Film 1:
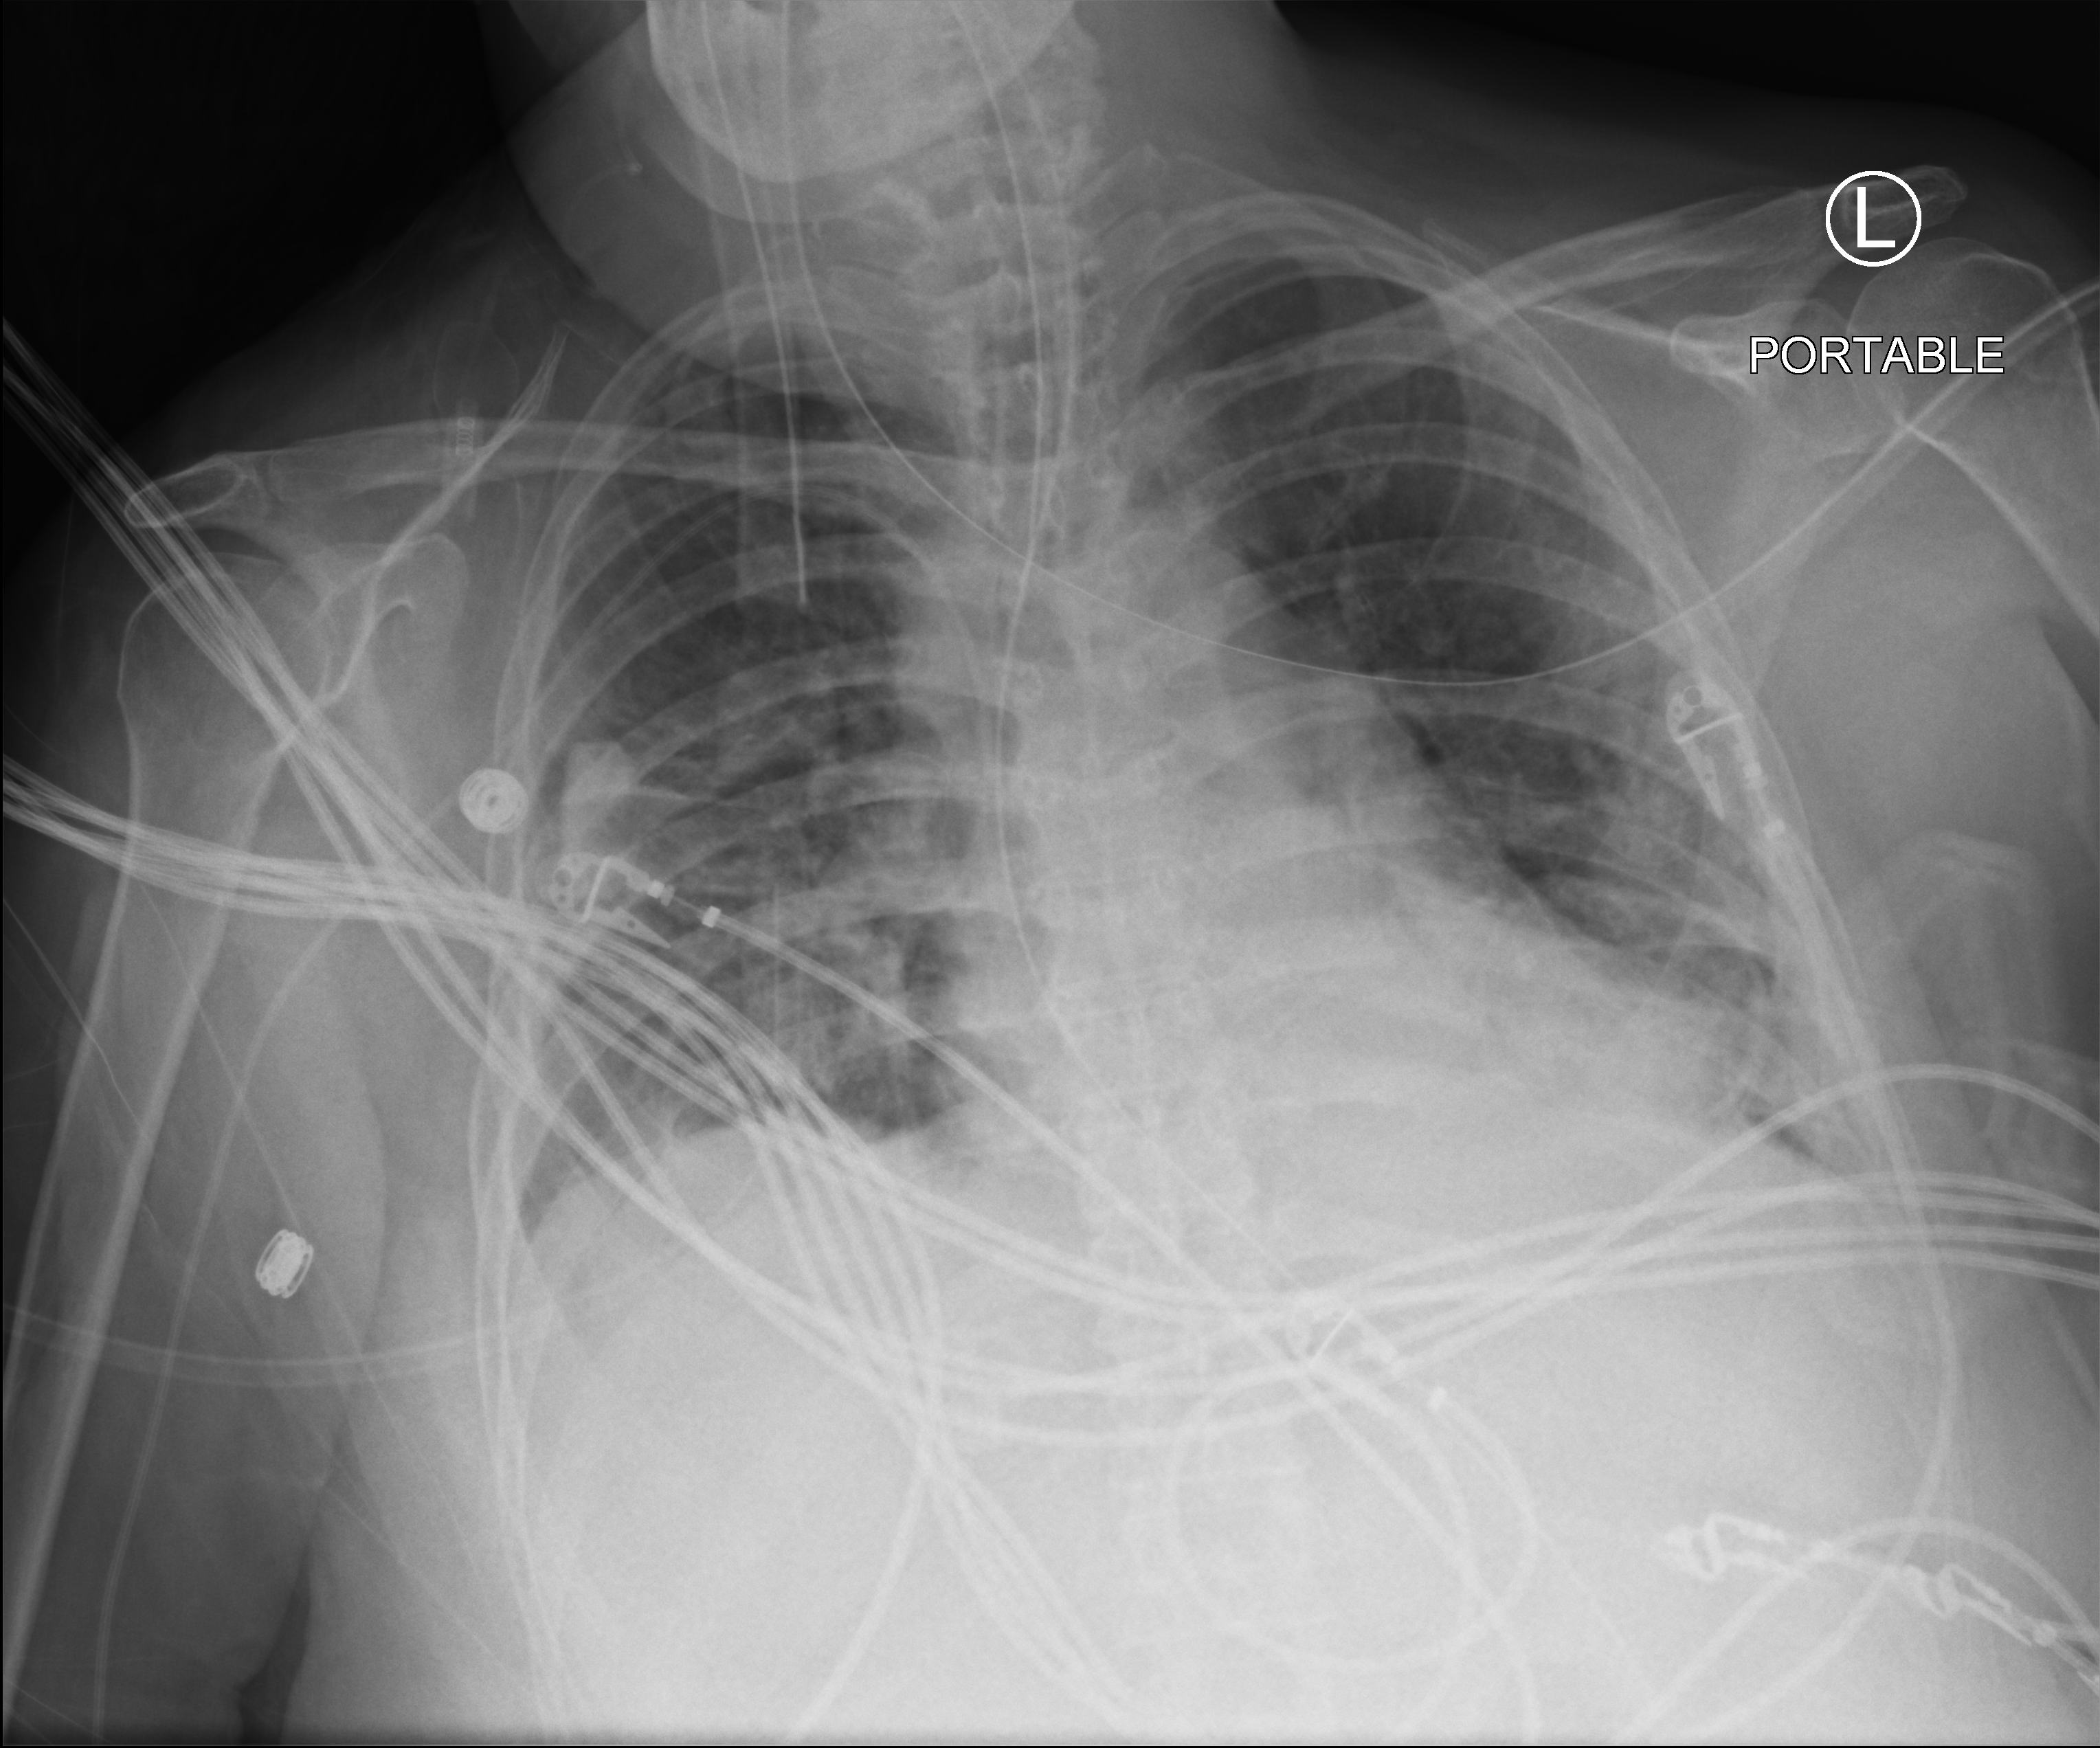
Frontal chest radiograph.
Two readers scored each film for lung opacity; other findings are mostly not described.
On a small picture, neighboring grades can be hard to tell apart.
Right lung: one reader saw ground-glass opacity, involving 25–50%; the other saw mixed opacity, mostly ground-glass, involving 51–75%. Left lung: mixed opacity, mostly ground-glass, involving 25–75% (readers differ).
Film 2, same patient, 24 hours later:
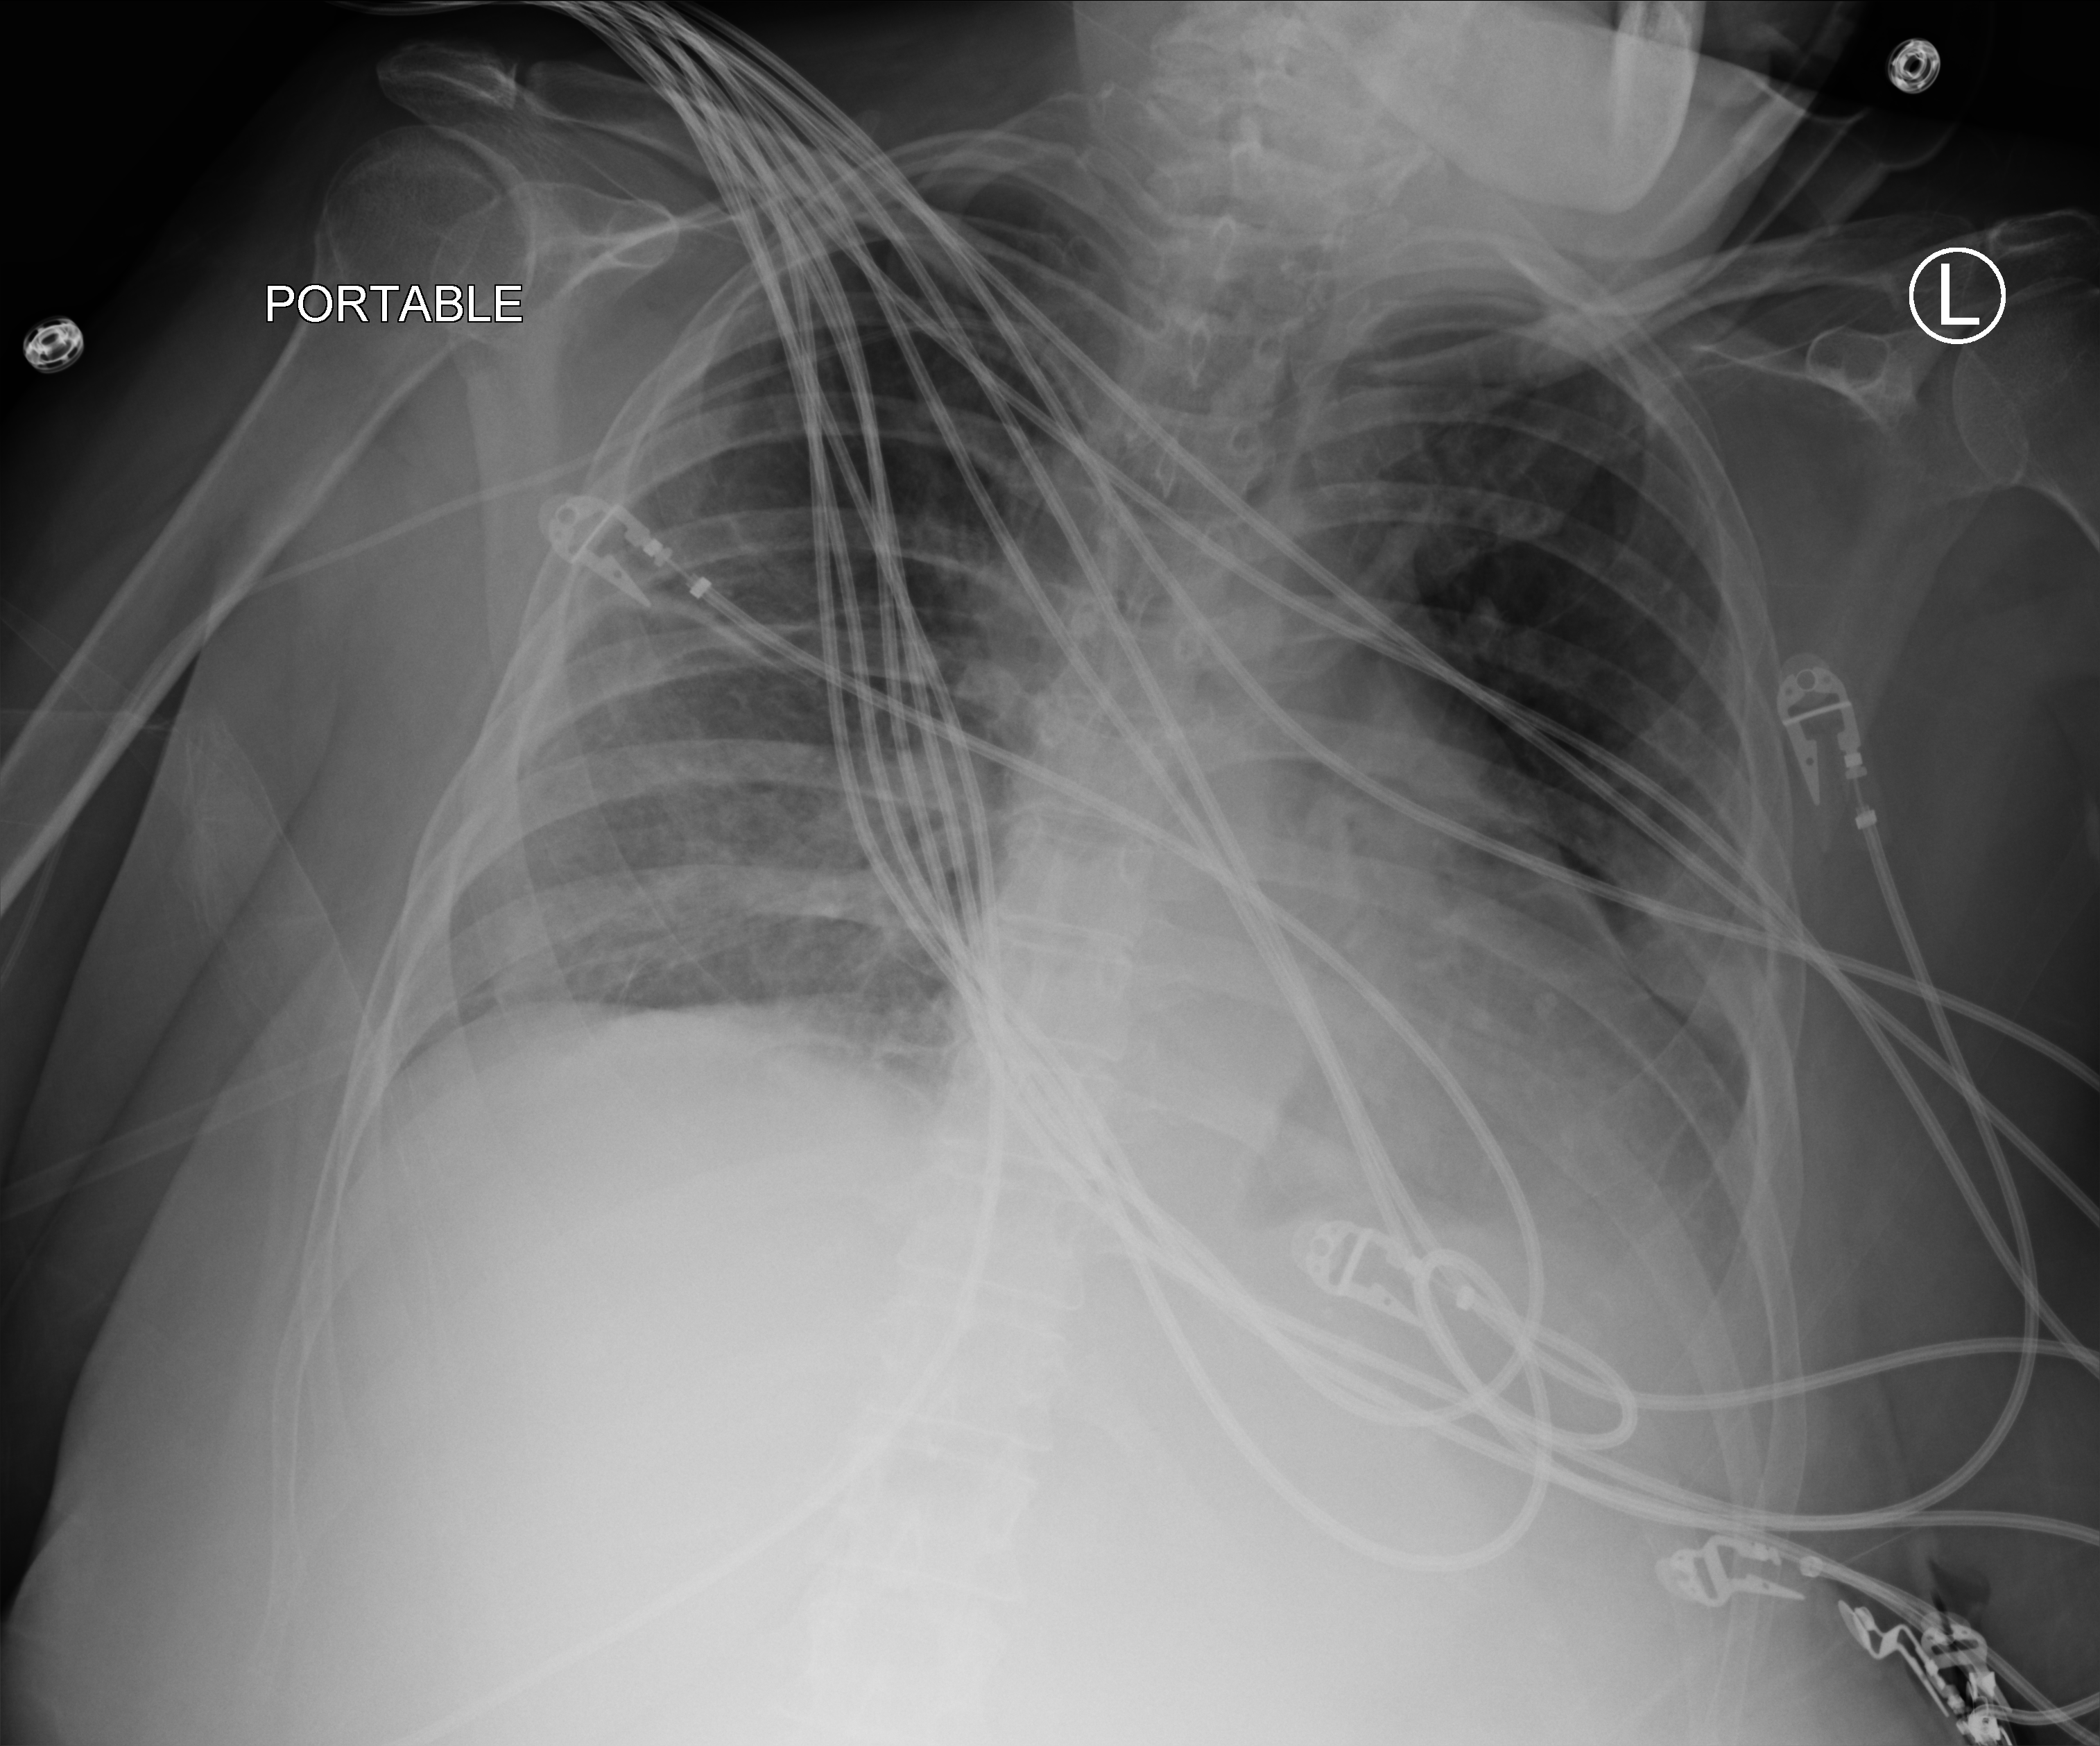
Right lung: ground-glass opacity, involving 25–75% (readers differ). Left lung: ground-glass opacity, involving 25–75% (readers differ).
Mean total extent is 5 of 8 on both the first and the last film.